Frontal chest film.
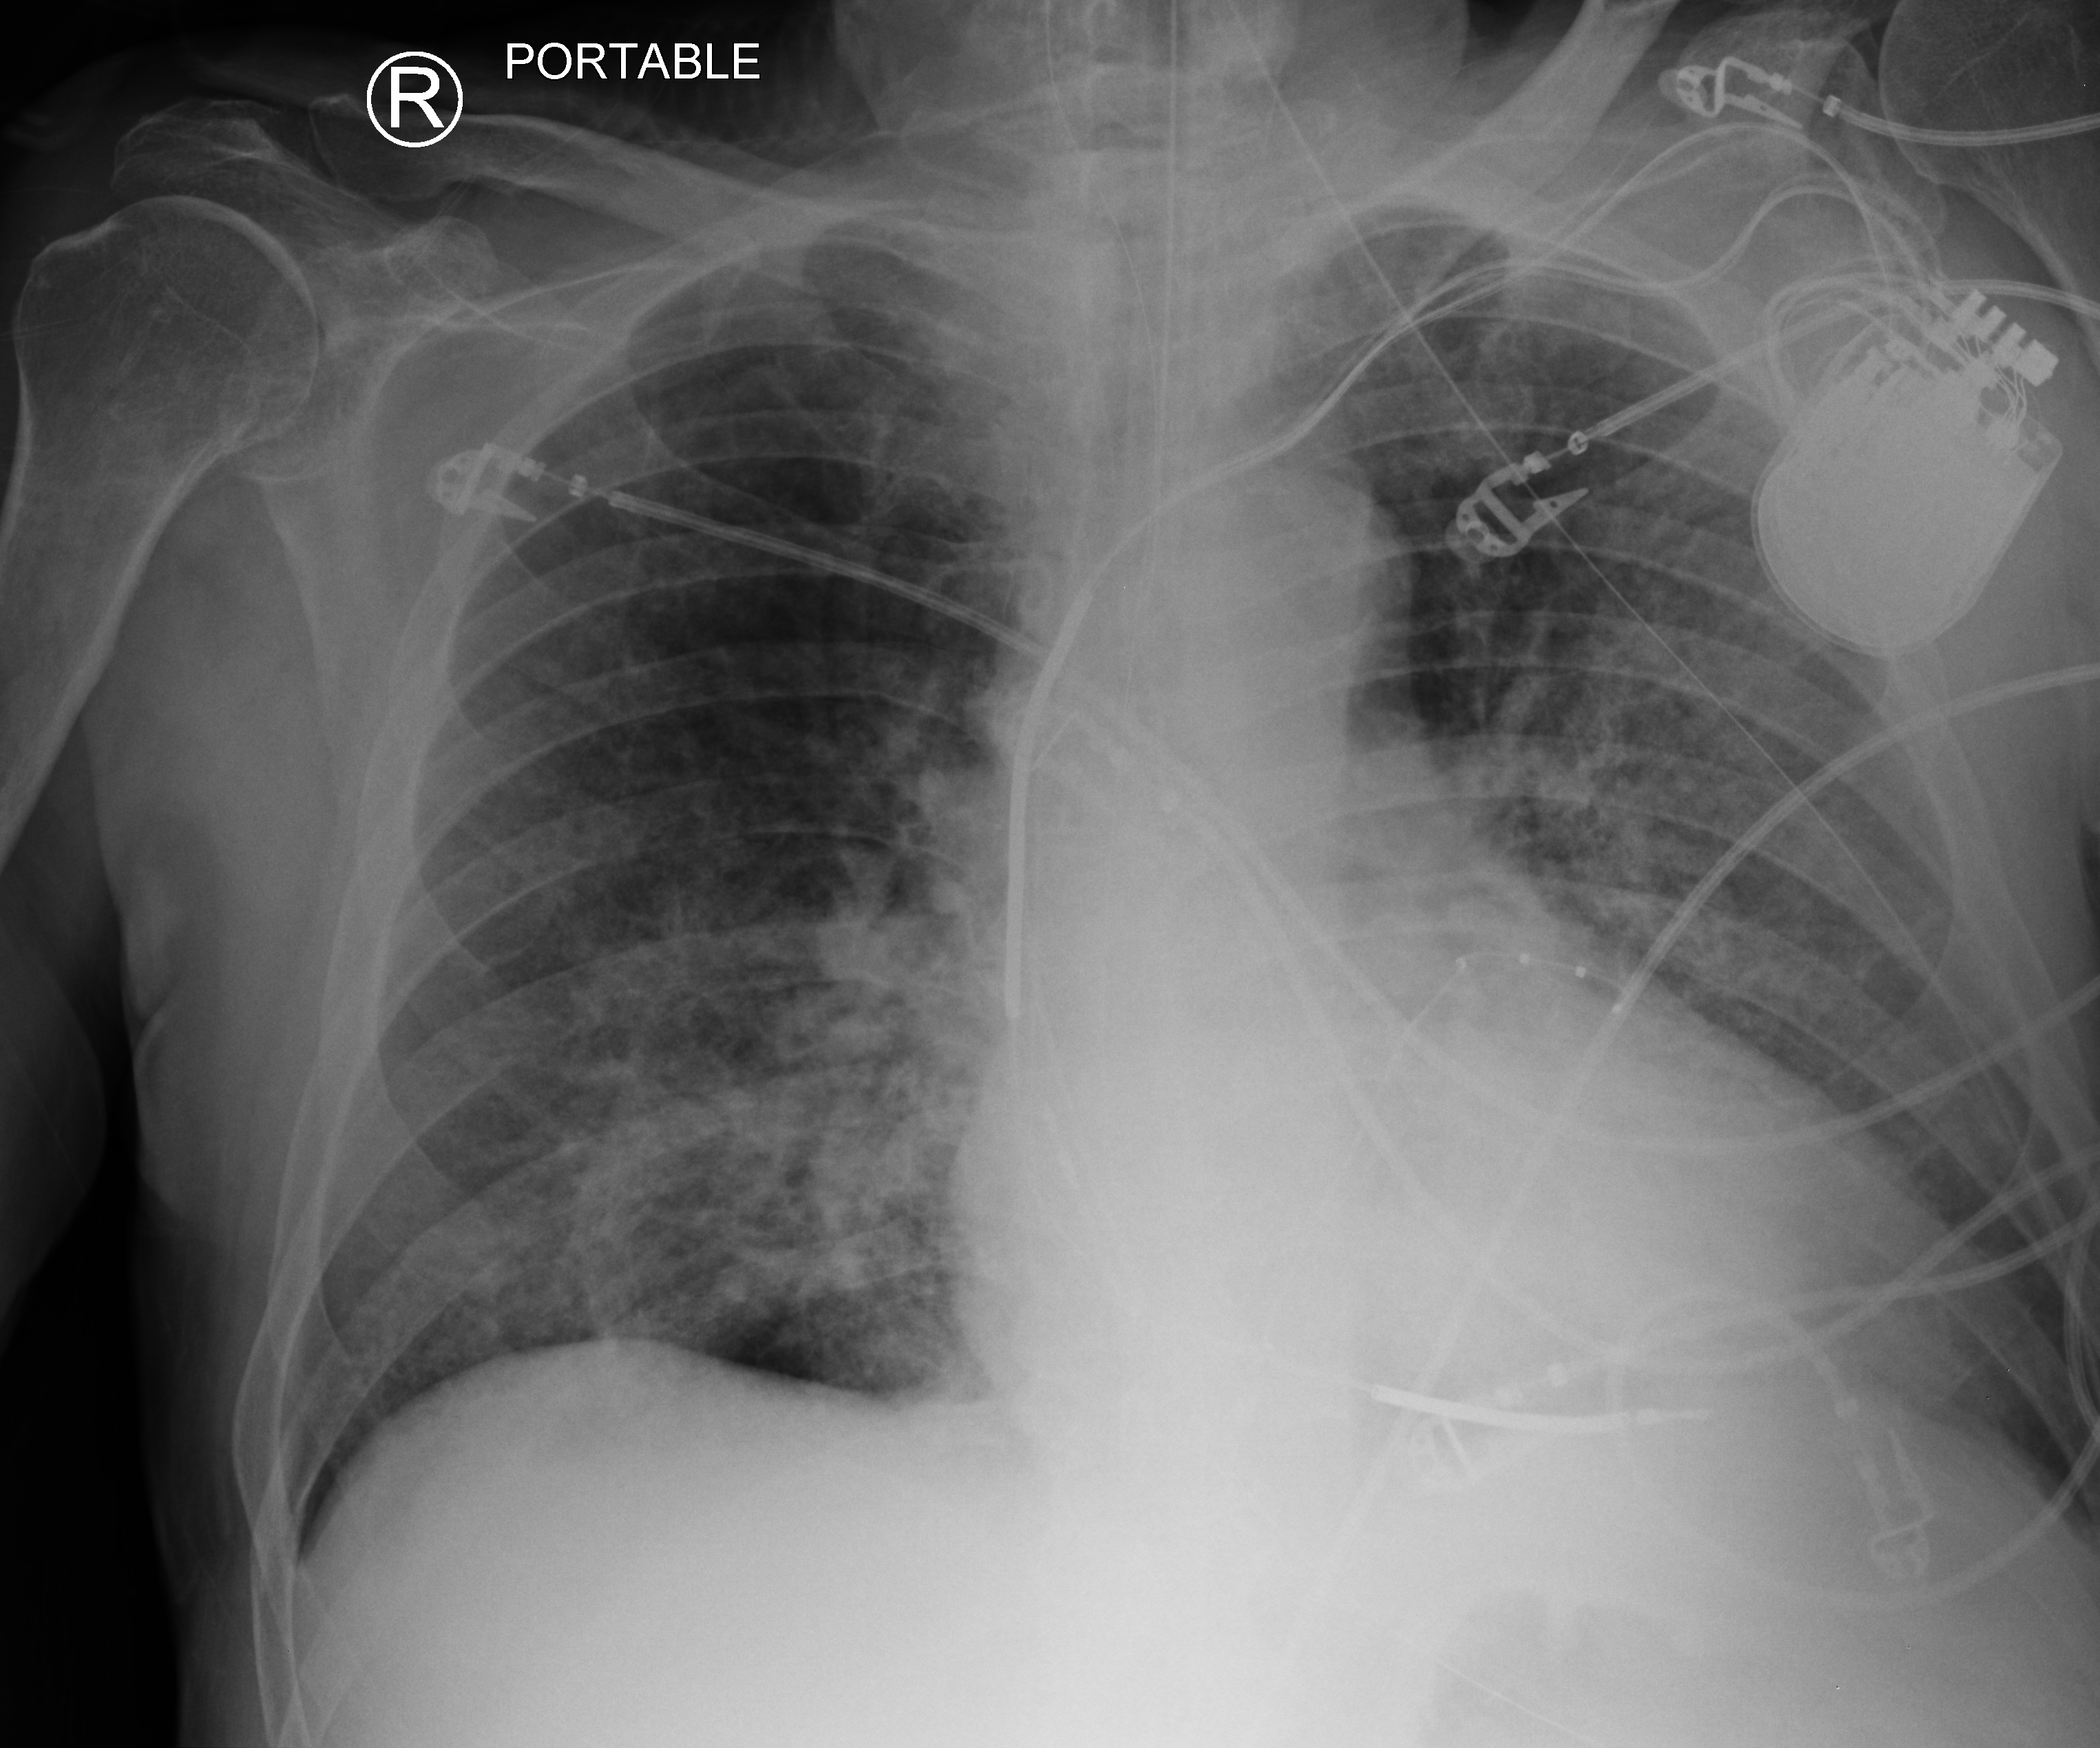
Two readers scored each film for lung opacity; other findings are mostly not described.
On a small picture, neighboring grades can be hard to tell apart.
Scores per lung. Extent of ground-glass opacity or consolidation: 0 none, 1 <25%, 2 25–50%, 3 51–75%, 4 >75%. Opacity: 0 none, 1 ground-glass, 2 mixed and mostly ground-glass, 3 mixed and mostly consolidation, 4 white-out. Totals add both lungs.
Reader 1: extent right 3, left 3 (total 6); opacity right 3, left 3 (total 6).
Reader 2: extent right 2, left 3 (total 5); opacity right 2, left 2 (total 4).